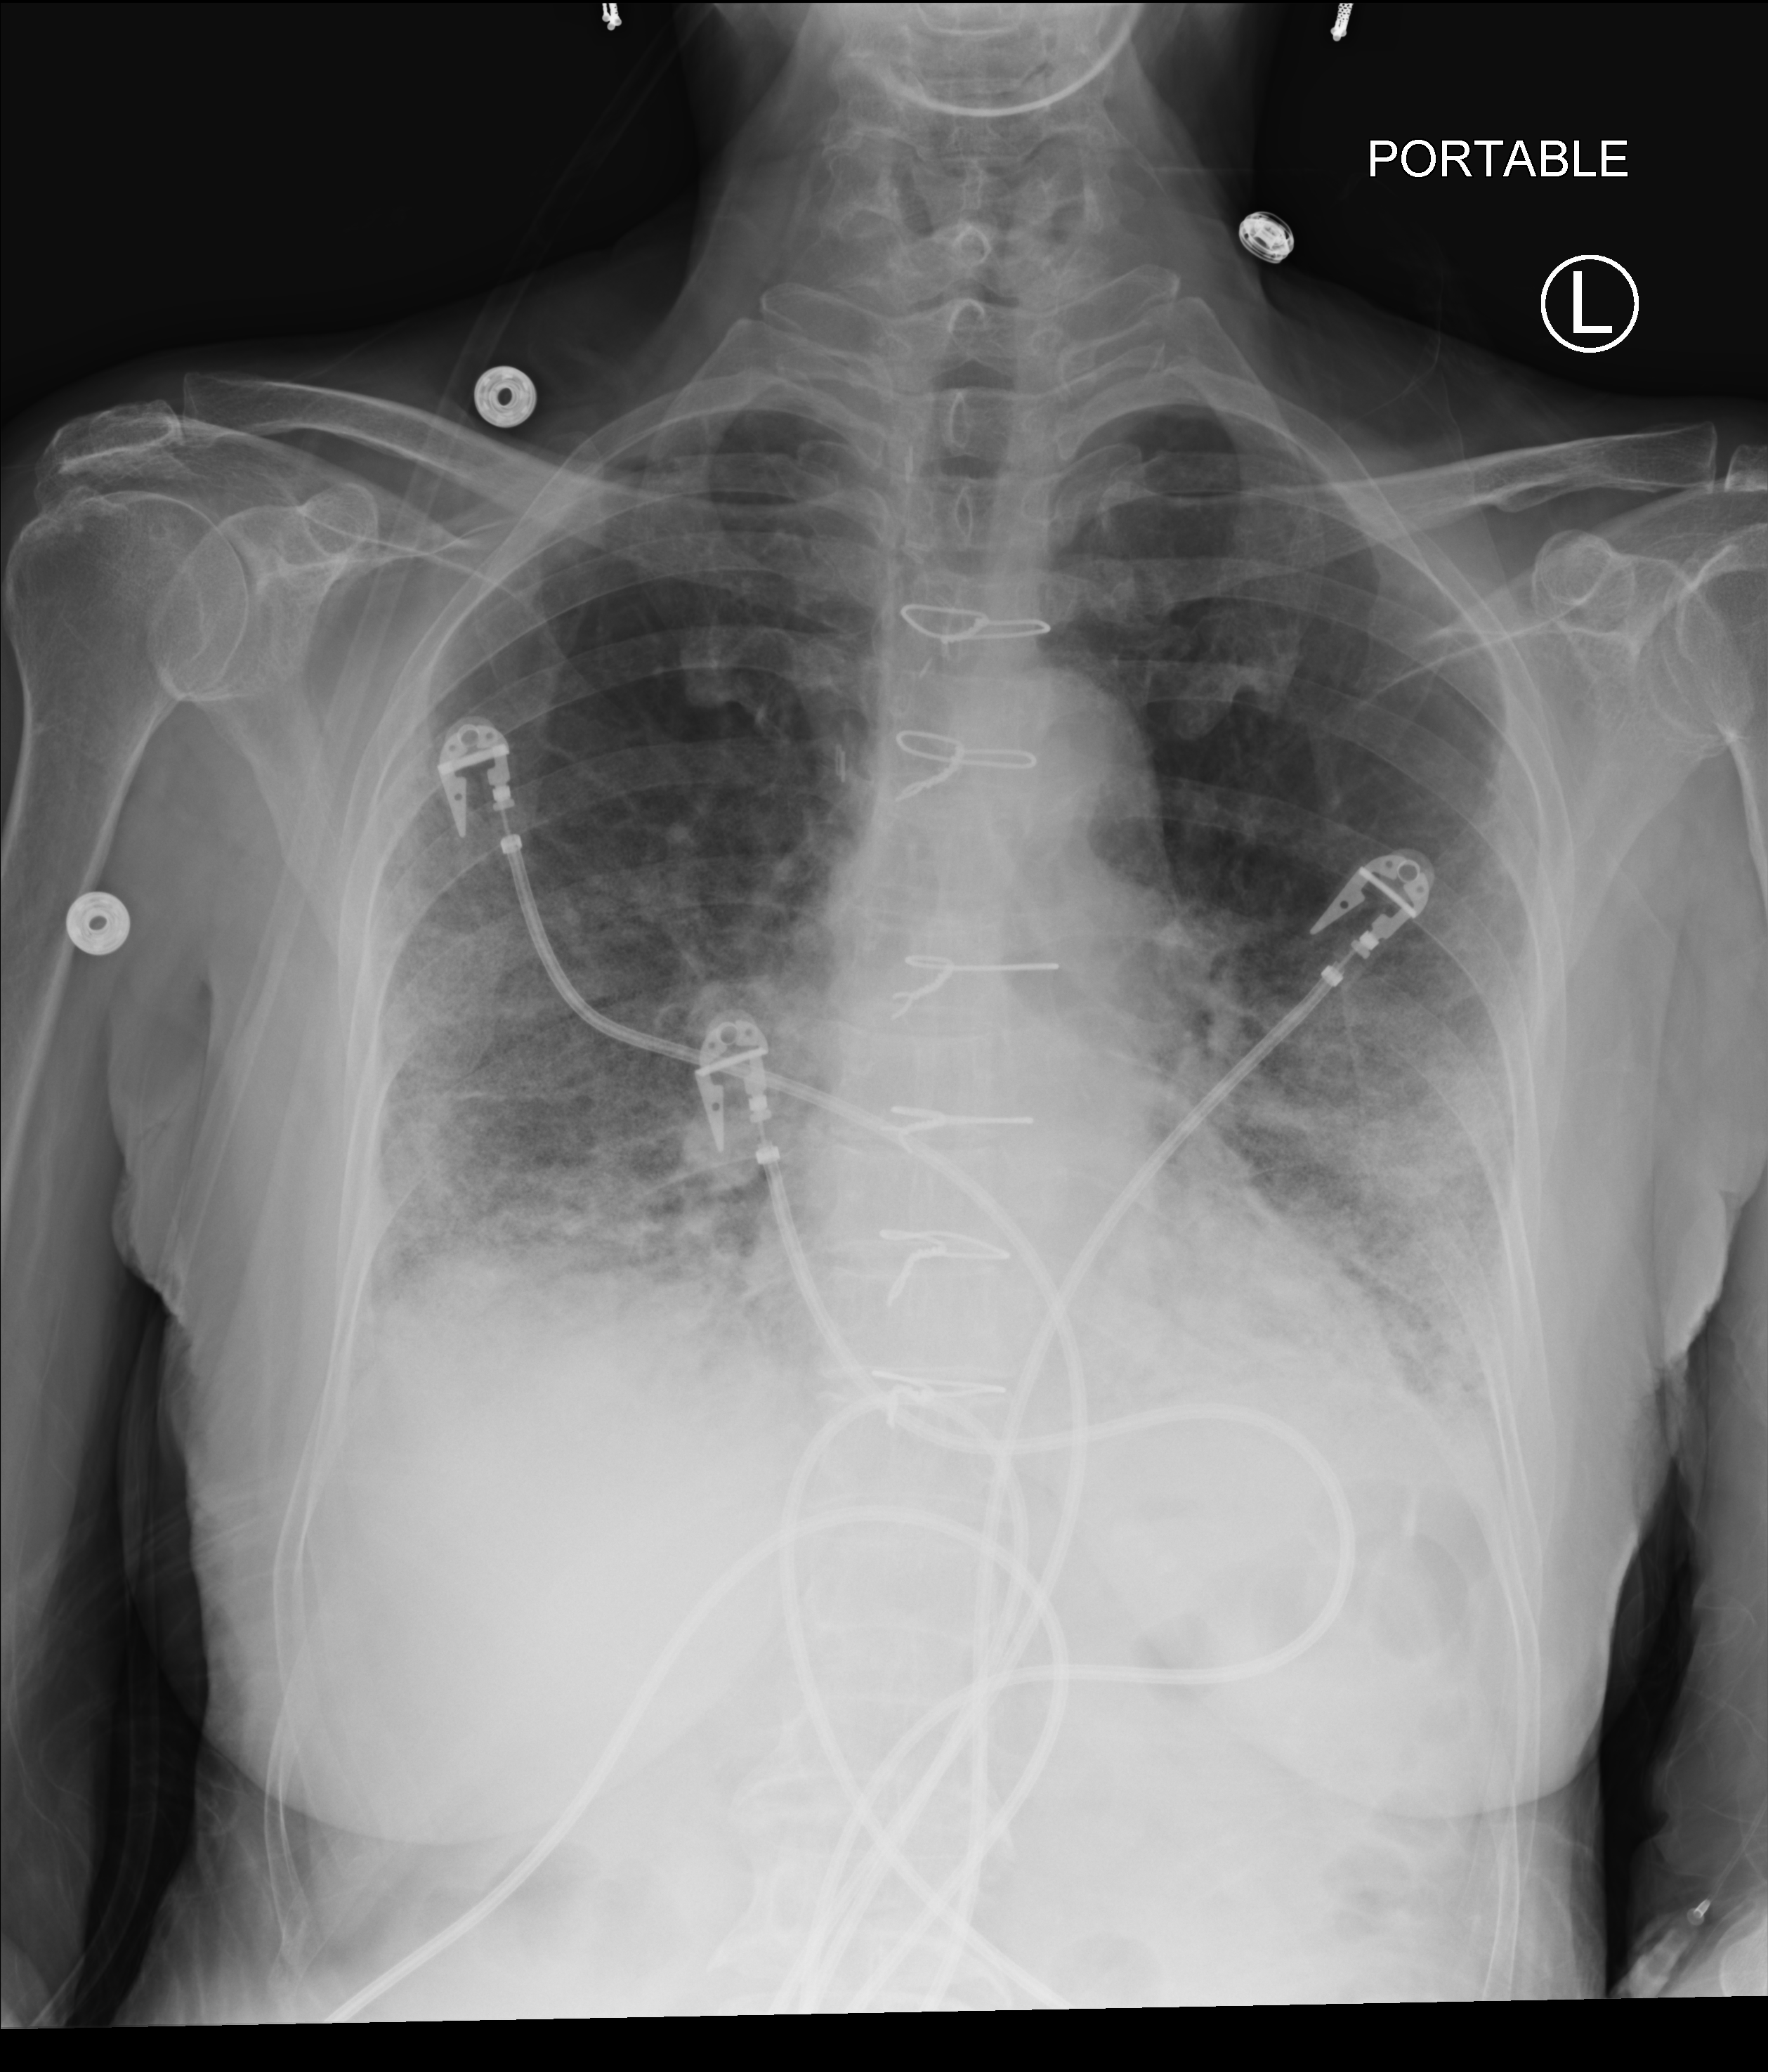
Chest X-ray, frontal view.
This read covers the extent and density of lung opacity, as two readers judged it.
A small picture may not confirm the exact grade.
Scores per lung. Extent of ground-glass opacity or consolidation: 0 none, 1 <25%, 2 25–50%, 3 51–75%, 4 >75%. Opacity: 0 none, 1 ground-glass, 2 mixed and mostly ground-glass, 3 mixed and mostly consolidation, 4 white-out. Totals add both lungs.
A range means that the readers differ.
Right lung extent 2, opacity 2; left lung extent 2, opacity 2. Mean totals: extent 4 of 8, opacity 4 of 8.